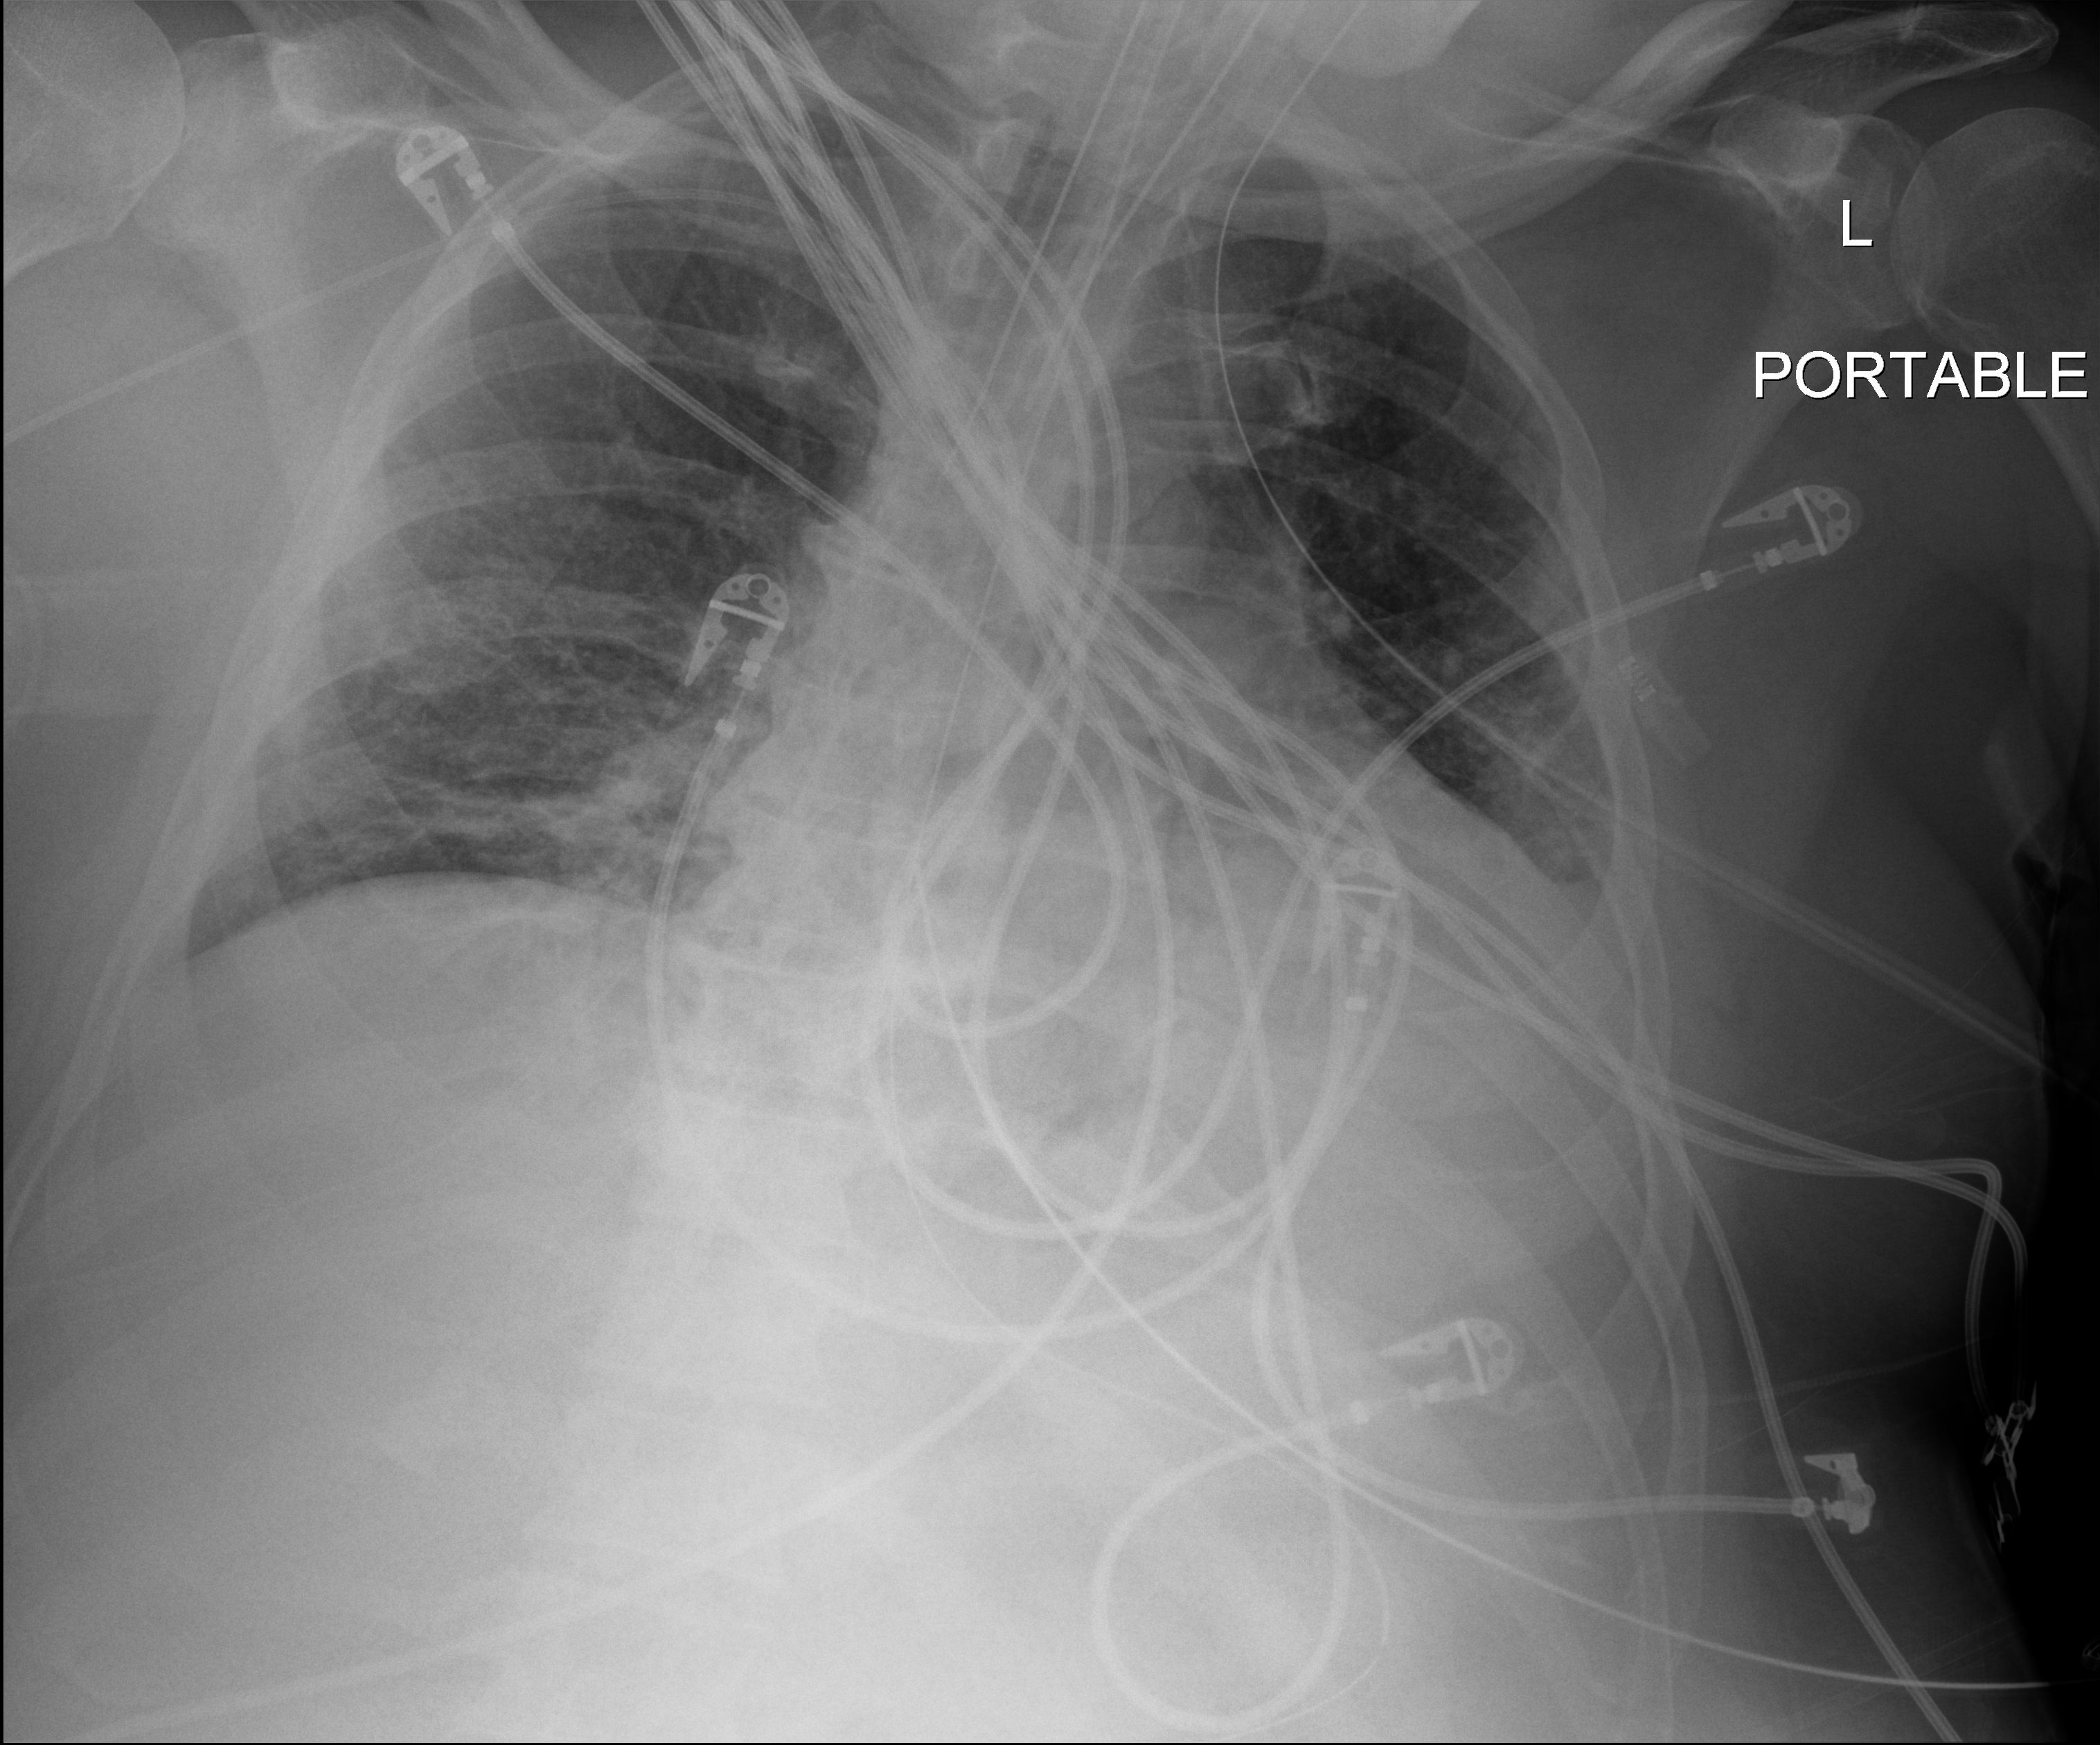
Chest X-ray, frontal view.
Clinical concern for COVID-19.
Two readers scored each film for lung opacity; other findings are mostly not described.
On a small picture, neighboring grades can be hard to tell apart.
Right lung: one reader saw ground-glass opacity, involving under 25%; the other saw mixed opacity, mostly ground-glass, involving under 25%. Left lung: one reader saw ground-glass opacity, involving 25–50%; the other saw mixed opacity, mostly ground-glass, involving under 25%.